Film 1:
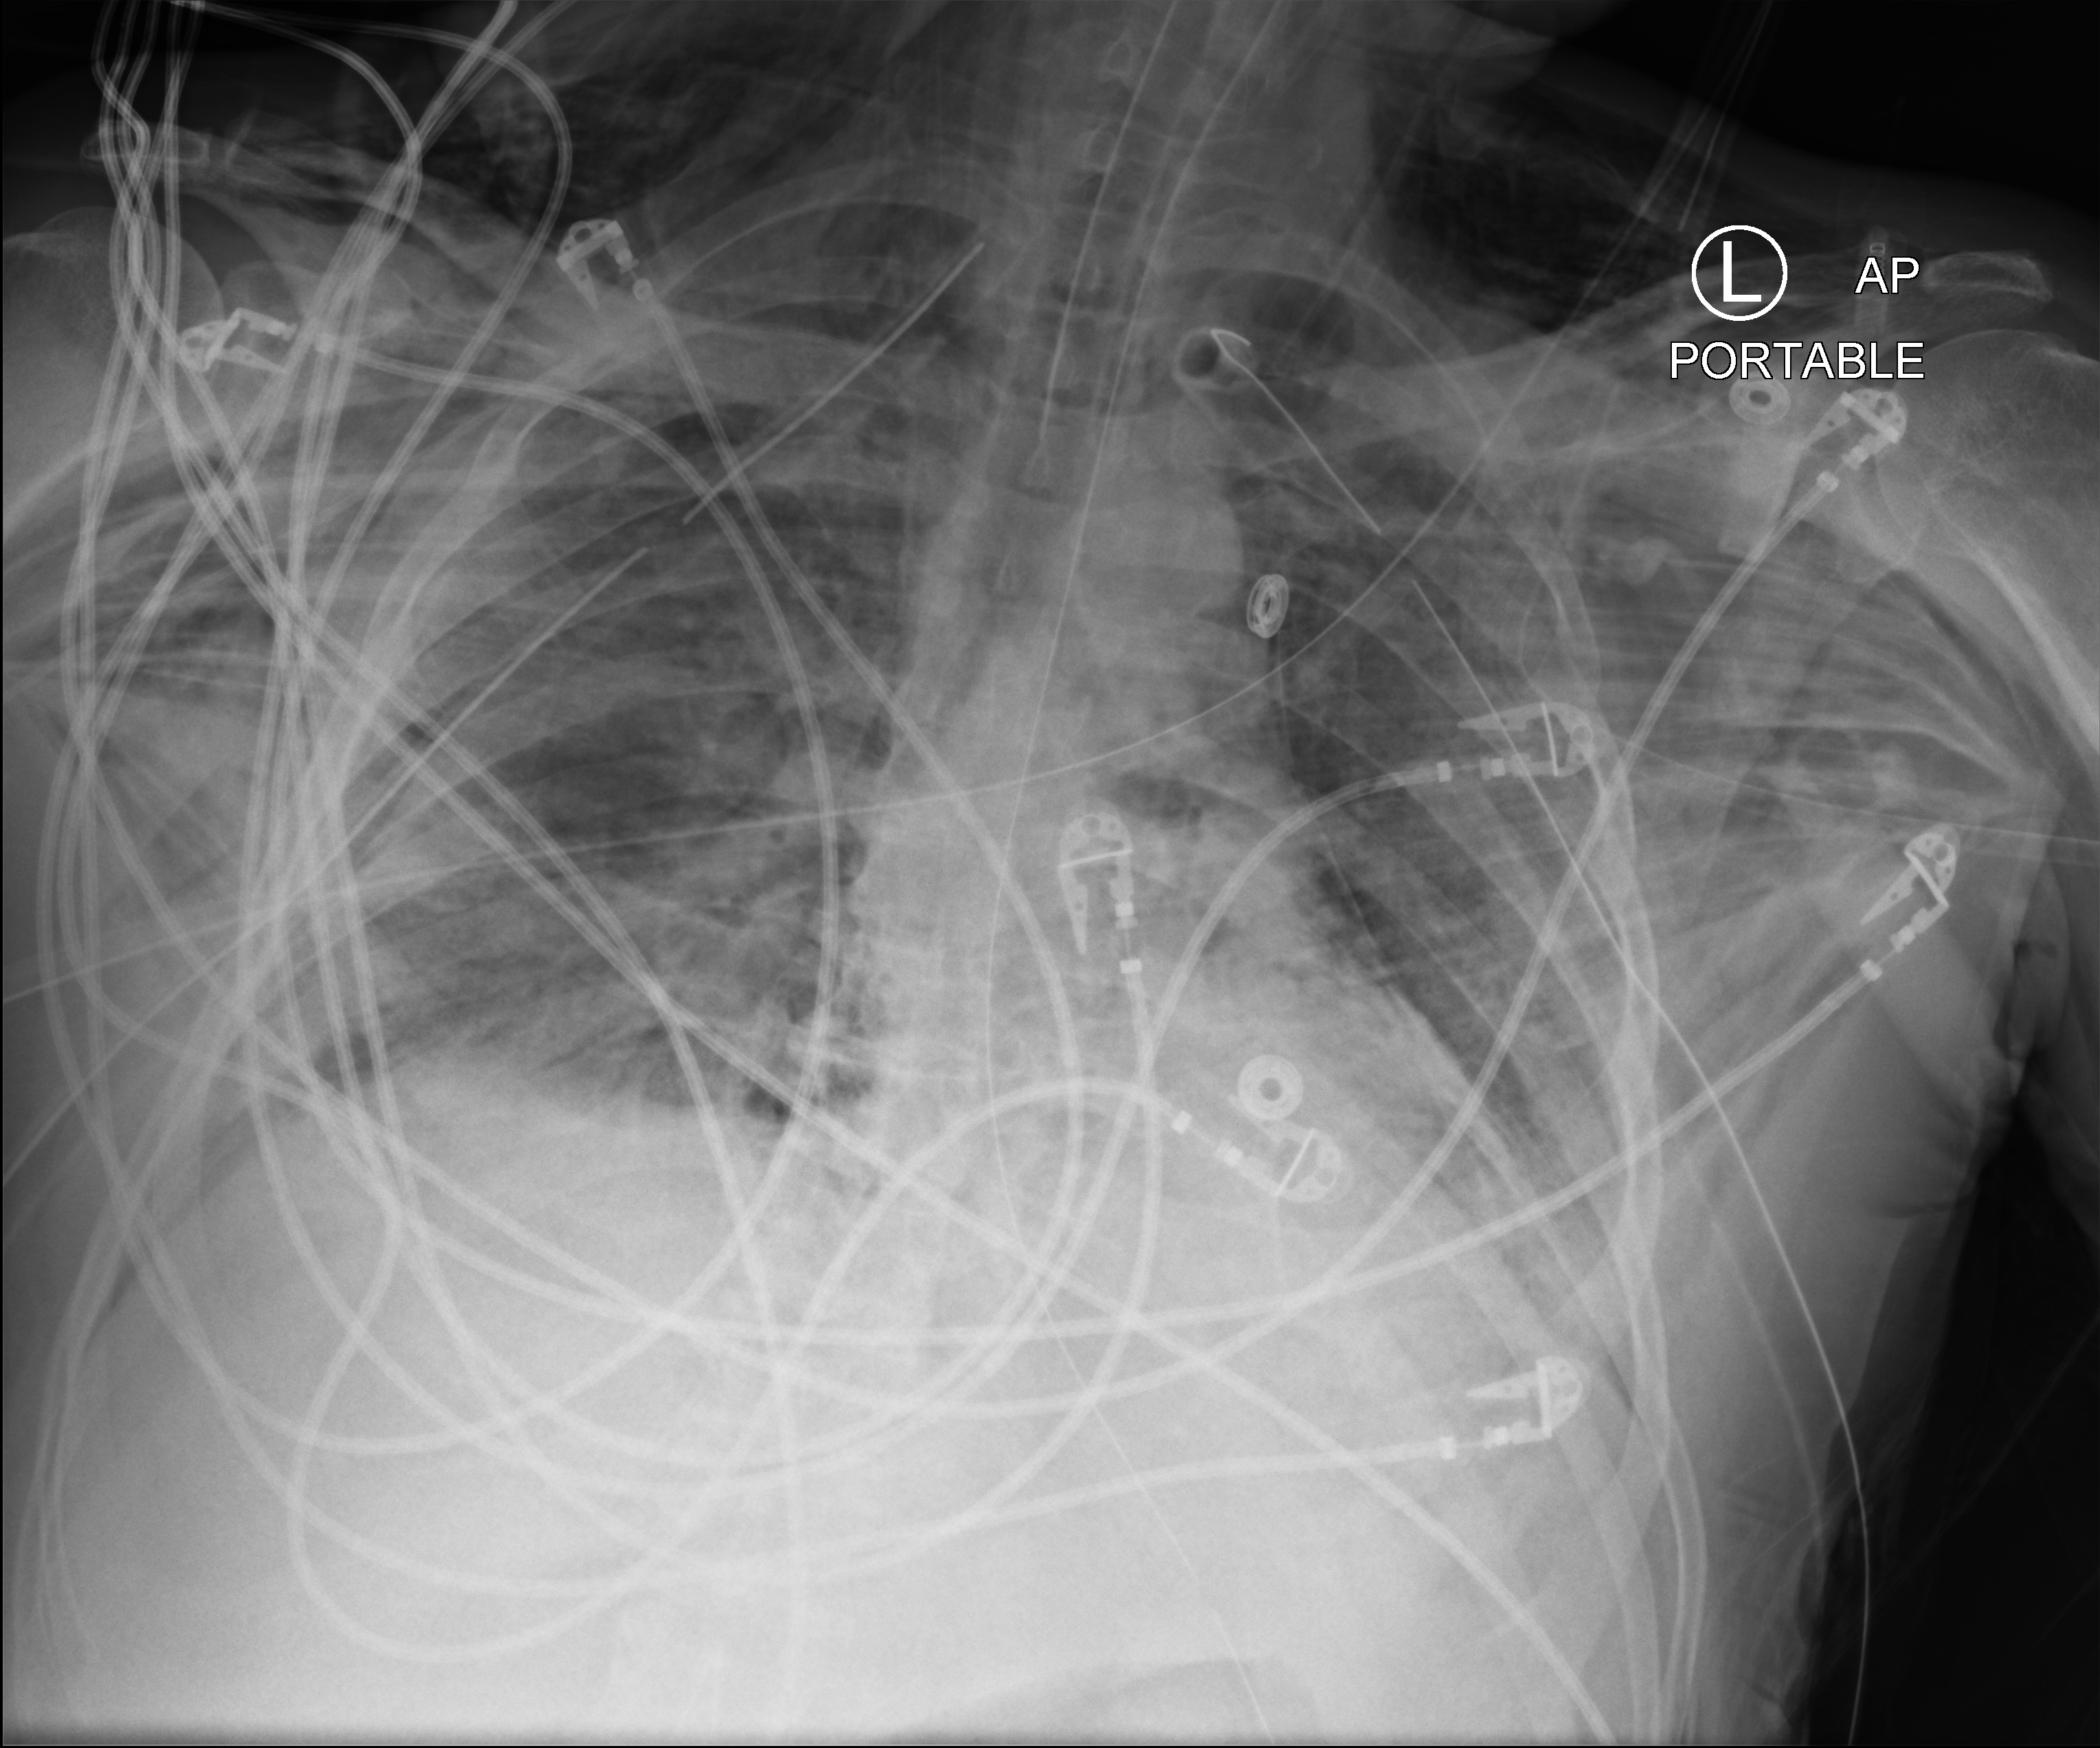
Frontal chest film.
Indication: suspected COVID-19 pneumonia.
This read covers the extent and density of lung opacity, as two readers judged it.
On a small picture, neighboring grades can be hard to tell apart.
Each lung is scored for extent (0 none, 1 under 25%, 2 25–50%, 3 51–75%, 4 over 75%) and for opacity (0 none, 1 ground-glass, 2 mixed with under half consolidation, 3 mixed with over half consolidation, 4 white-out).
Reader 1: extent right 4, left 4 (total 8); opacity right 3, left 2 (total 5).
Reader 2: extent right 4, left 4 (total 8); opacity right 2, left 2 (total 4).
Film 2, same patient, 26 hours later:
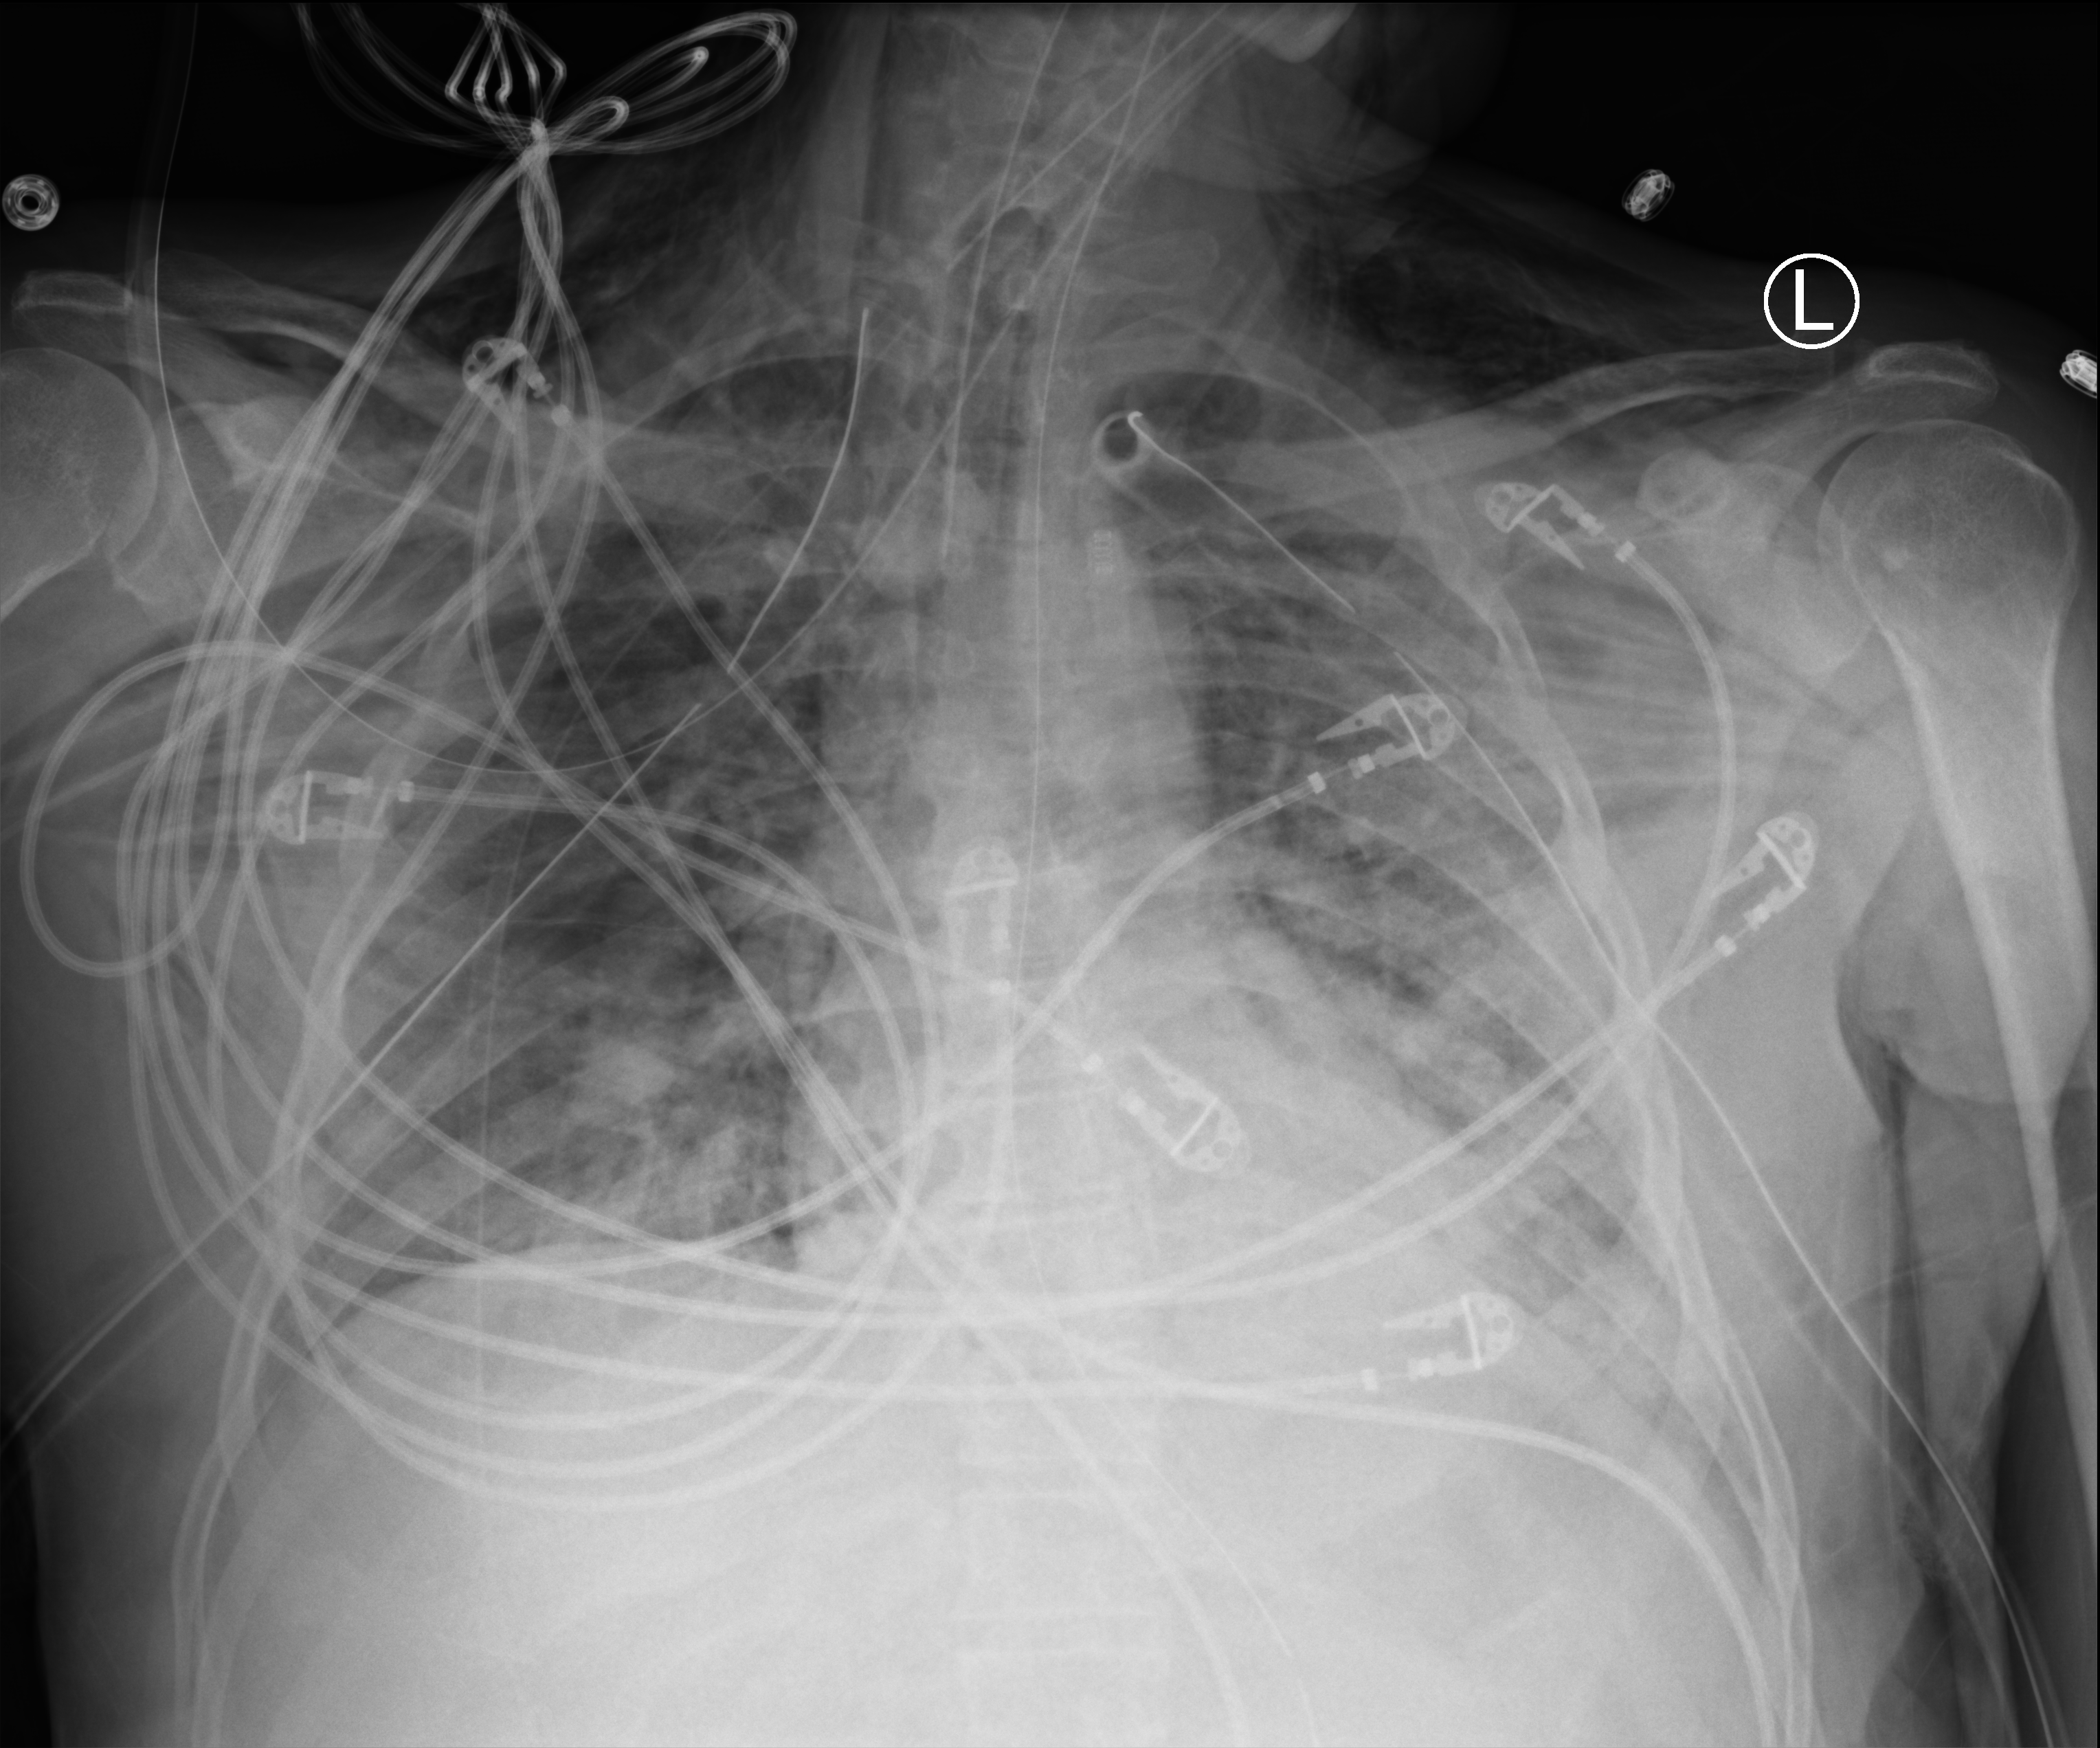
Reader 1: extent right 4, left 4 (total 8); opacity right 3, left 3 (total 6).
Reader 2: extent right 2, left 4 (total 6); opacity right 3, left 3 (total 6).
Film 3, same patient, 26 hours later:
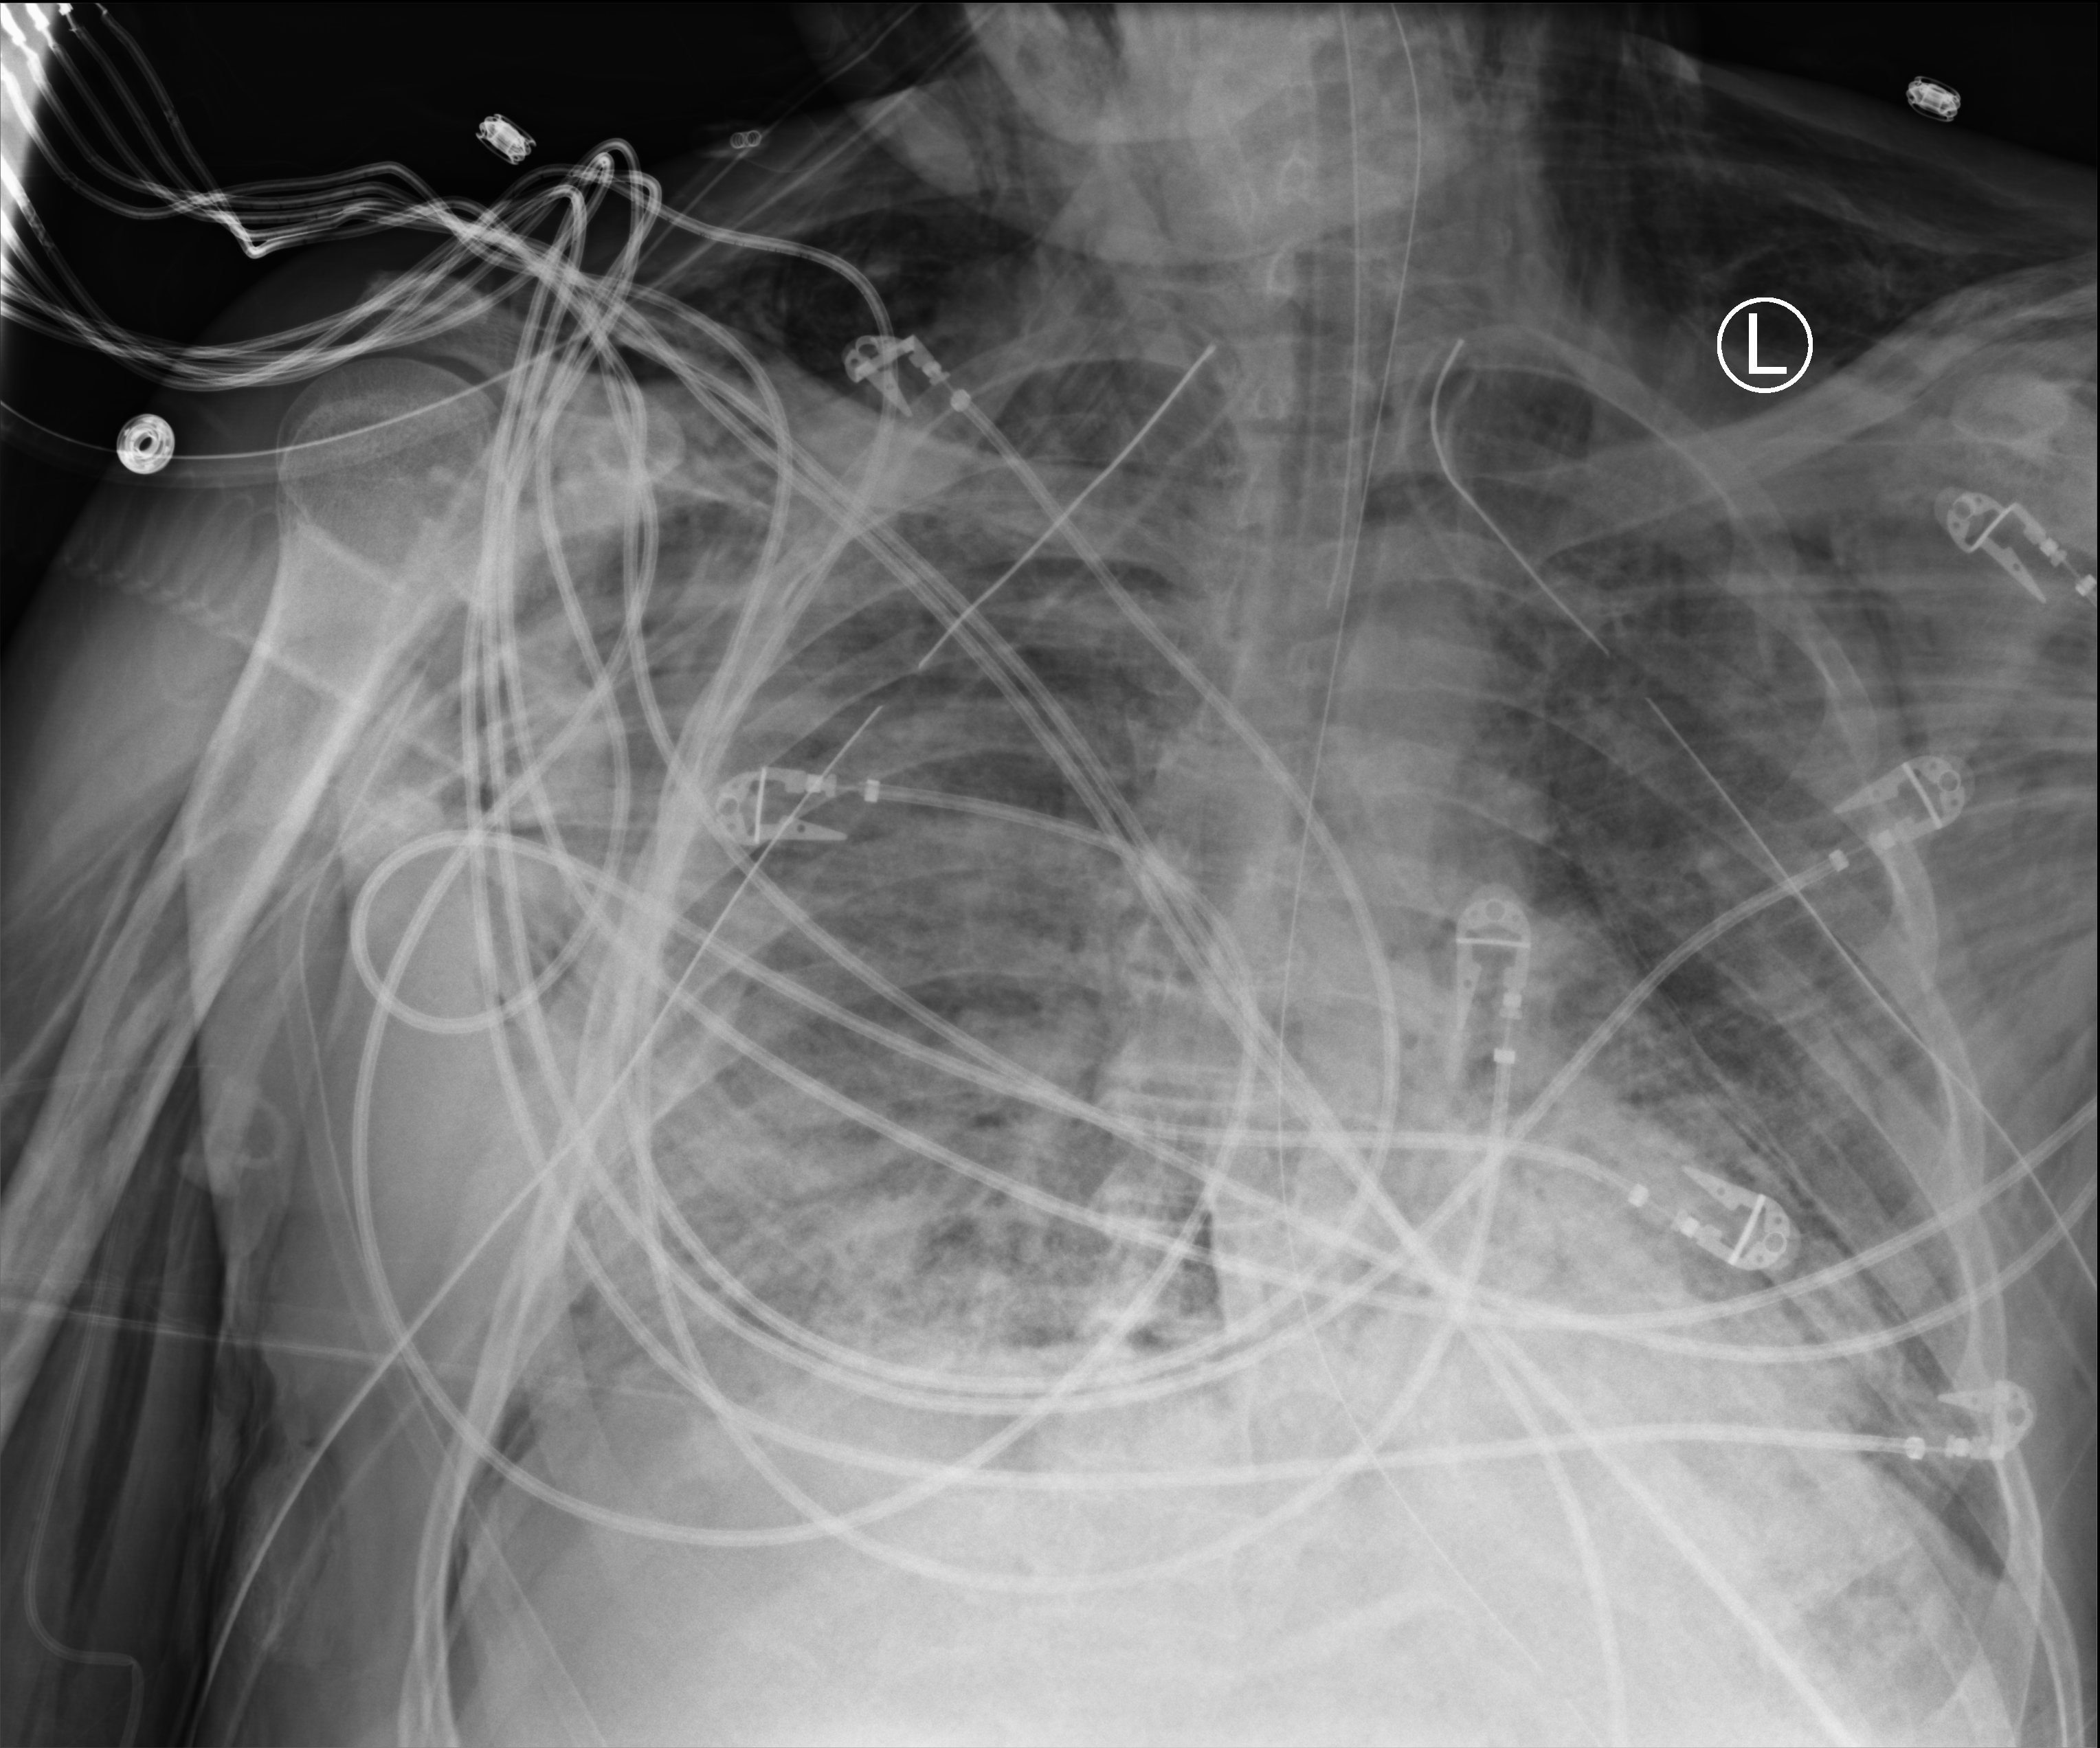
Reader 1: extent right 4, left 4 (total 8); opacity right 3, left 3 (total 6).
Reader 2: extent right 4, left 4 (total 8); opacity right 3, left 2 (total 5).
Mean total extent is 8 of 8 on both the first and the last film.